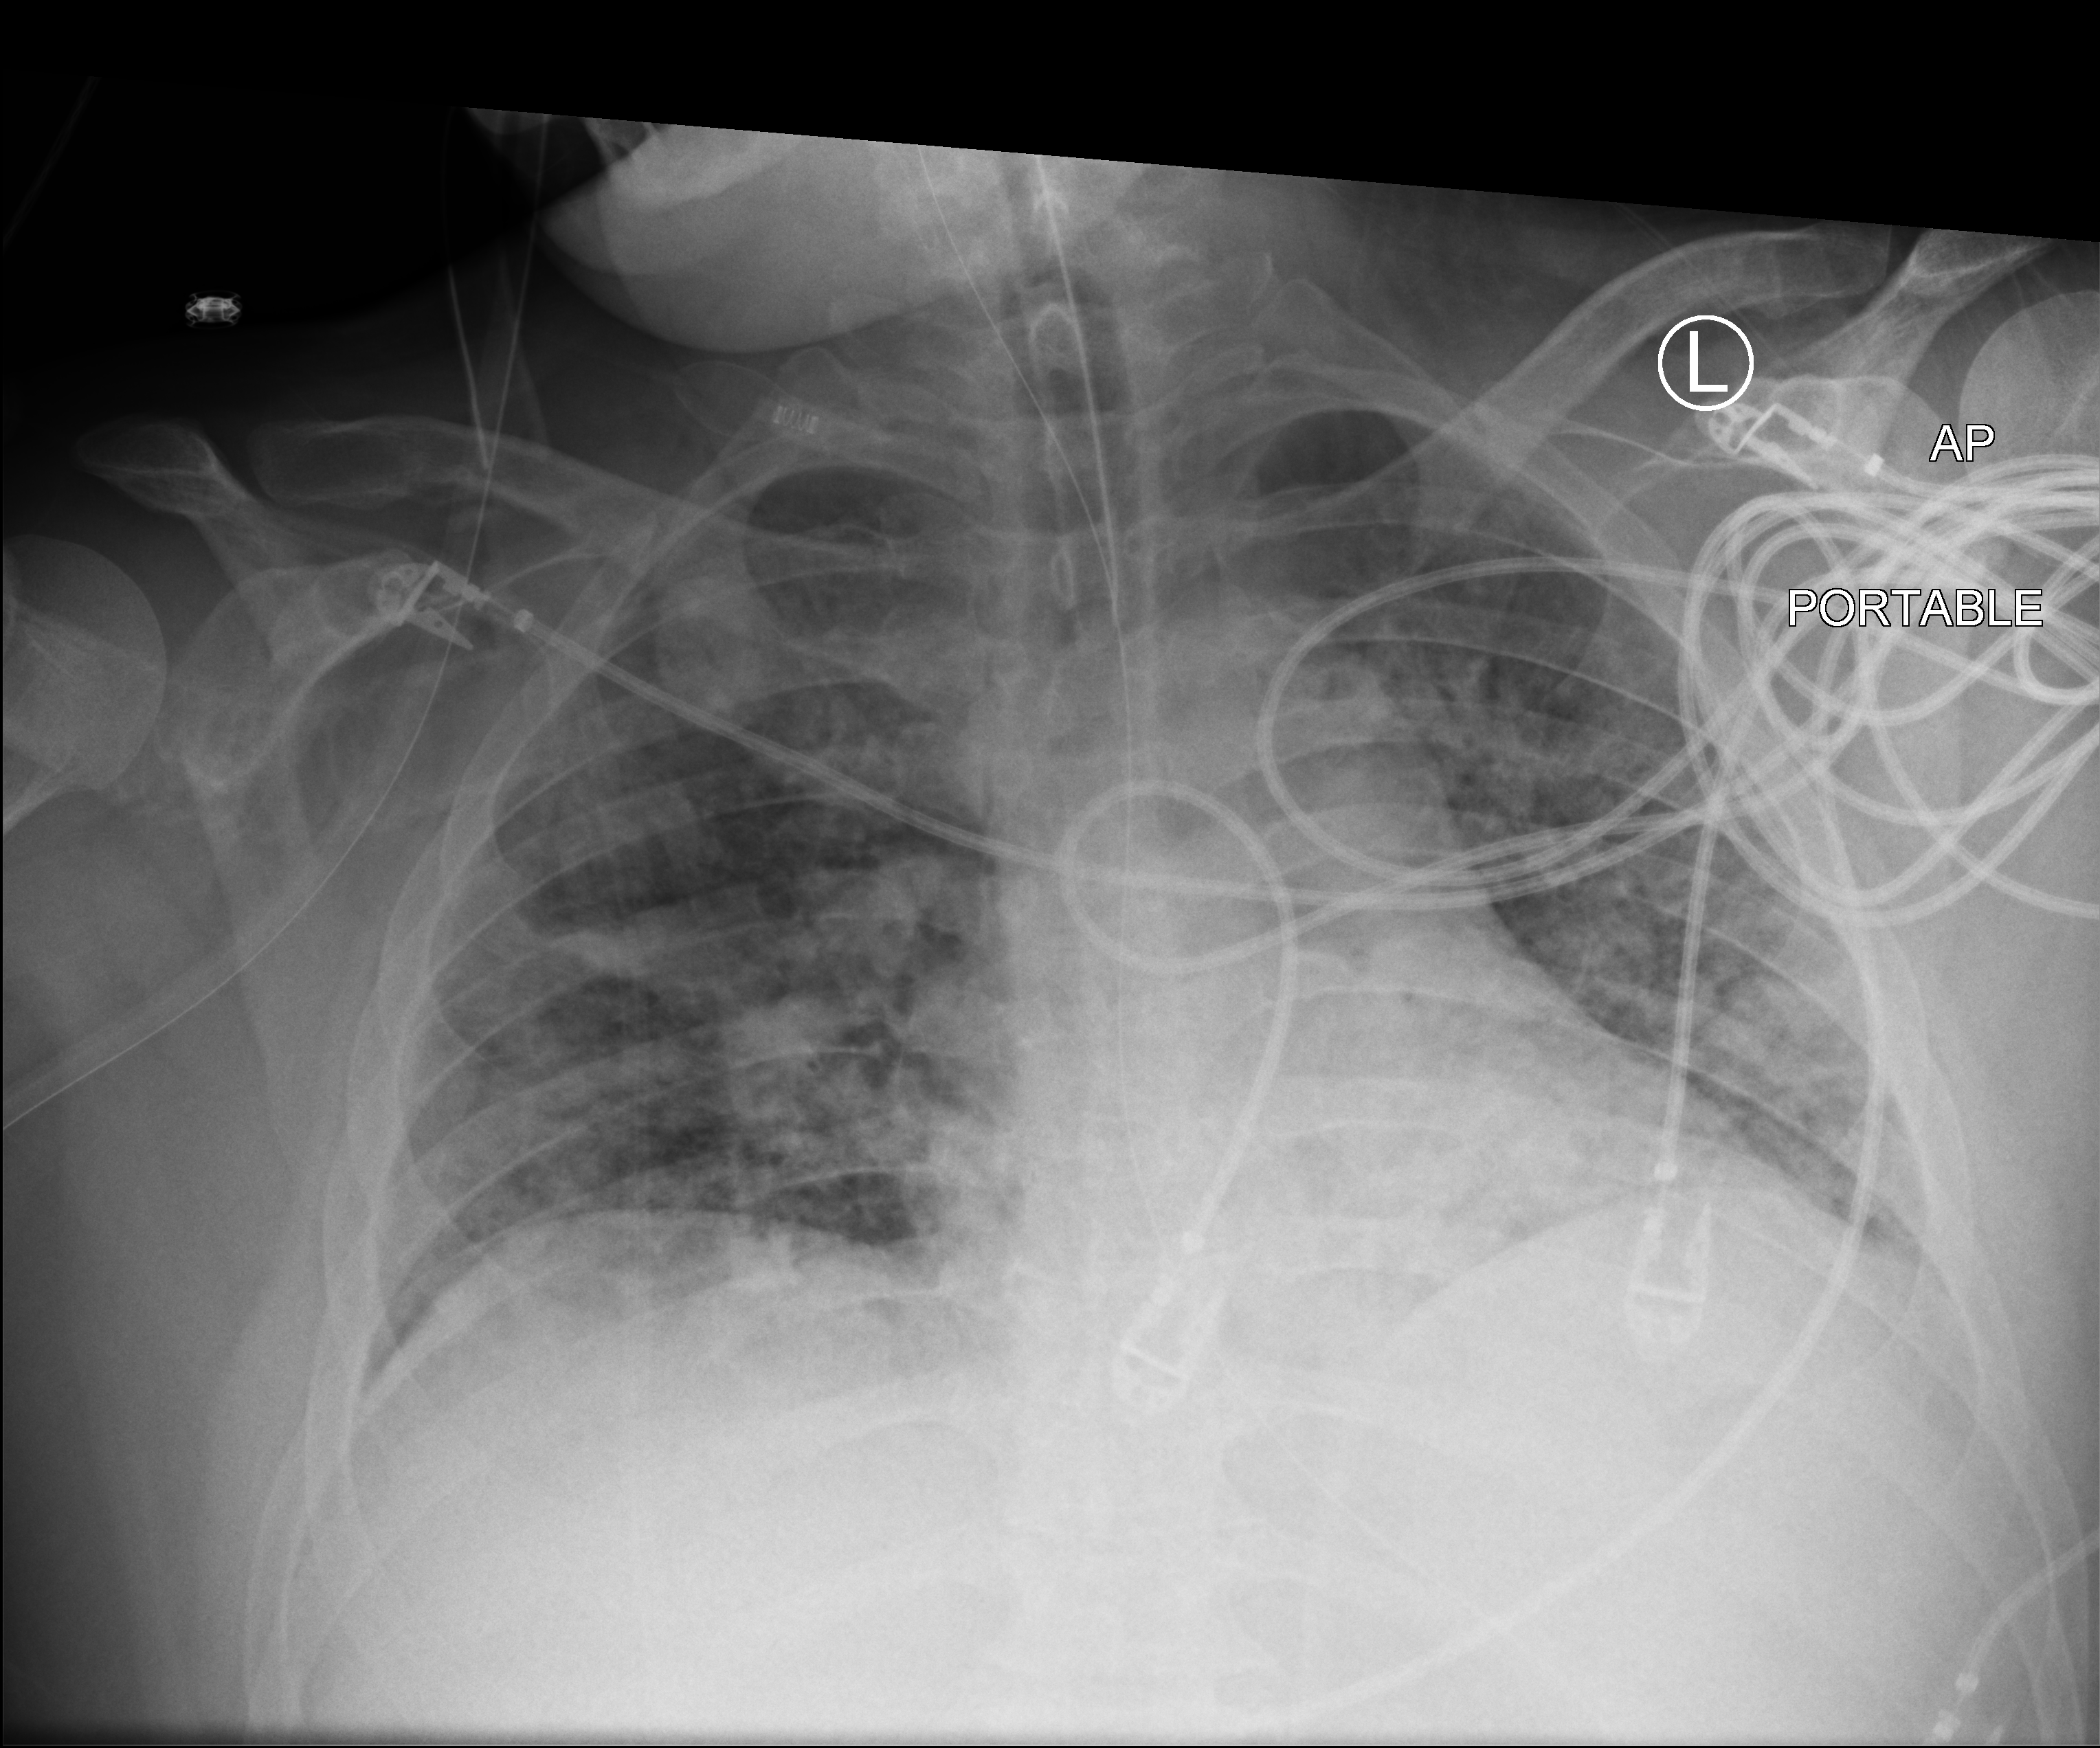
Frontal chest film.
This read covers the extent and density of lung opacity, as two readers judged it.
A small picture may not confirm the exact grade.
Right lung: mixed opacity, mostly ground-glass, involving over 75%. Left lung: mixed opacity, mostly ground-glass, involving over 75%.